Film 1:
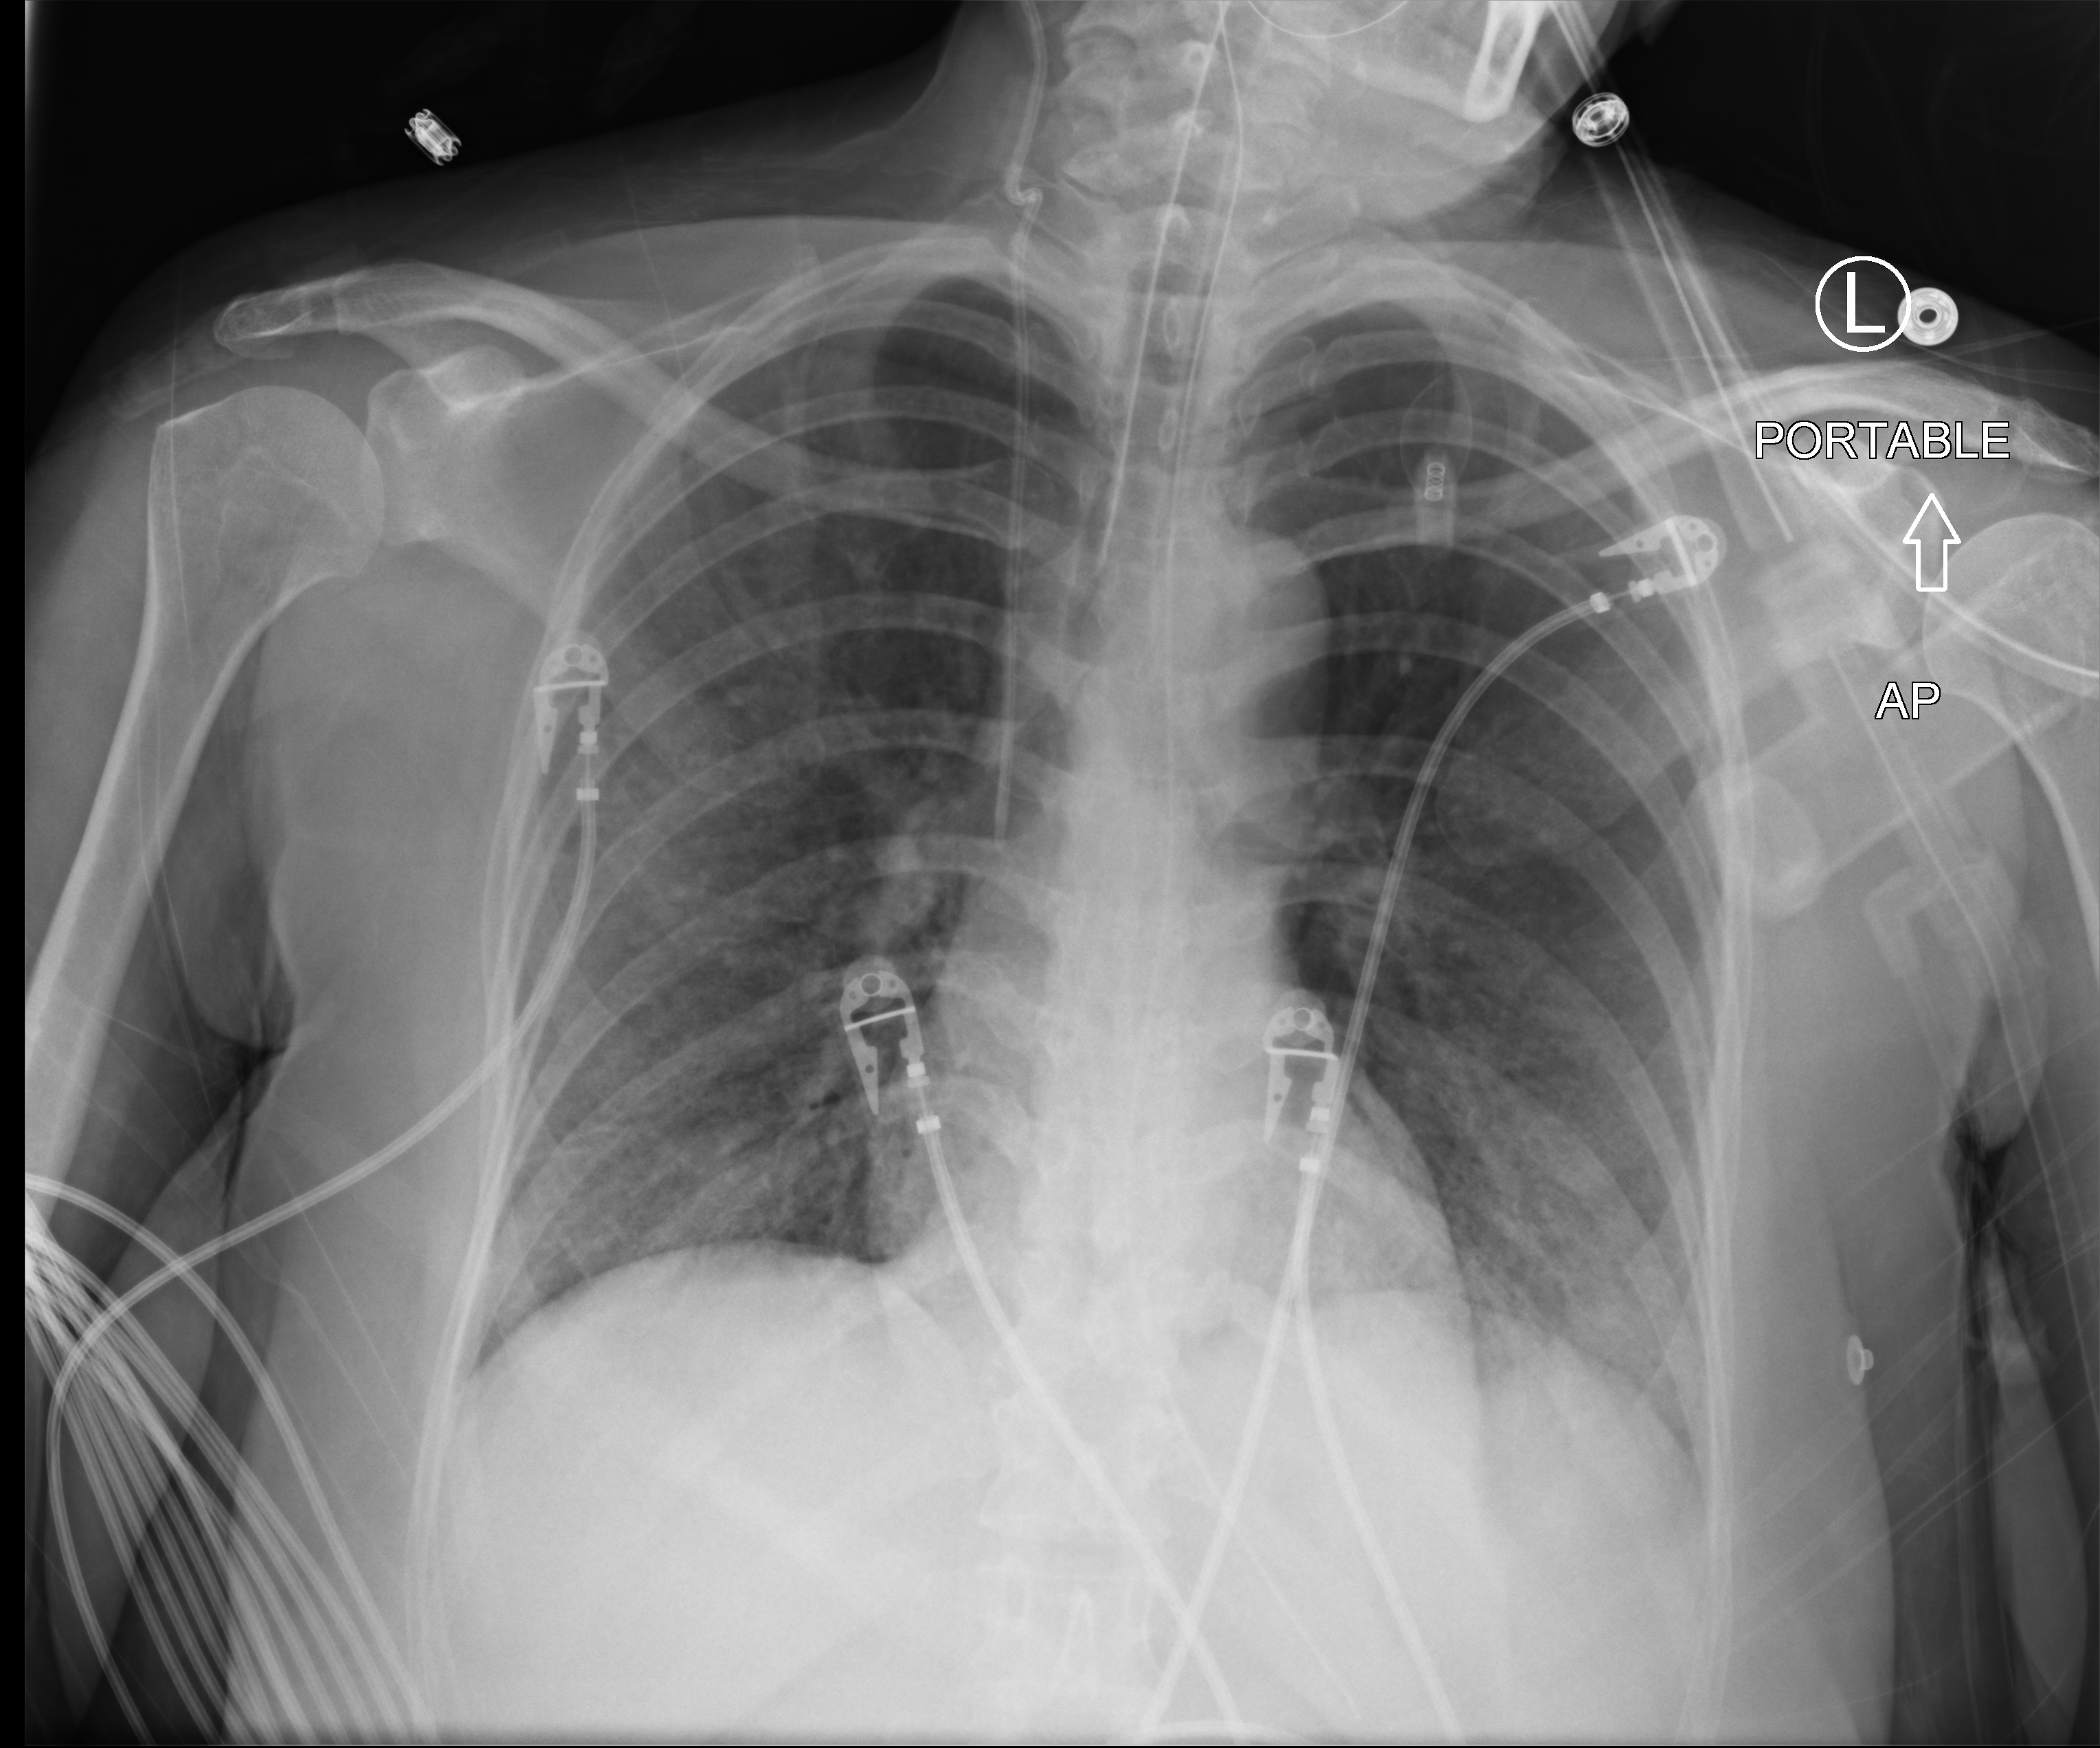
Chest X-ray, frontal view.
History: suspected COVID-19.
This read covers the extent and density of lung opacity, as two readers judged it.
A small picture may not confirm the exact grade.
Right lung: ground-glass opacity, involving 25–50%. Left lung: ground-glass opacity, involving 25–50%.
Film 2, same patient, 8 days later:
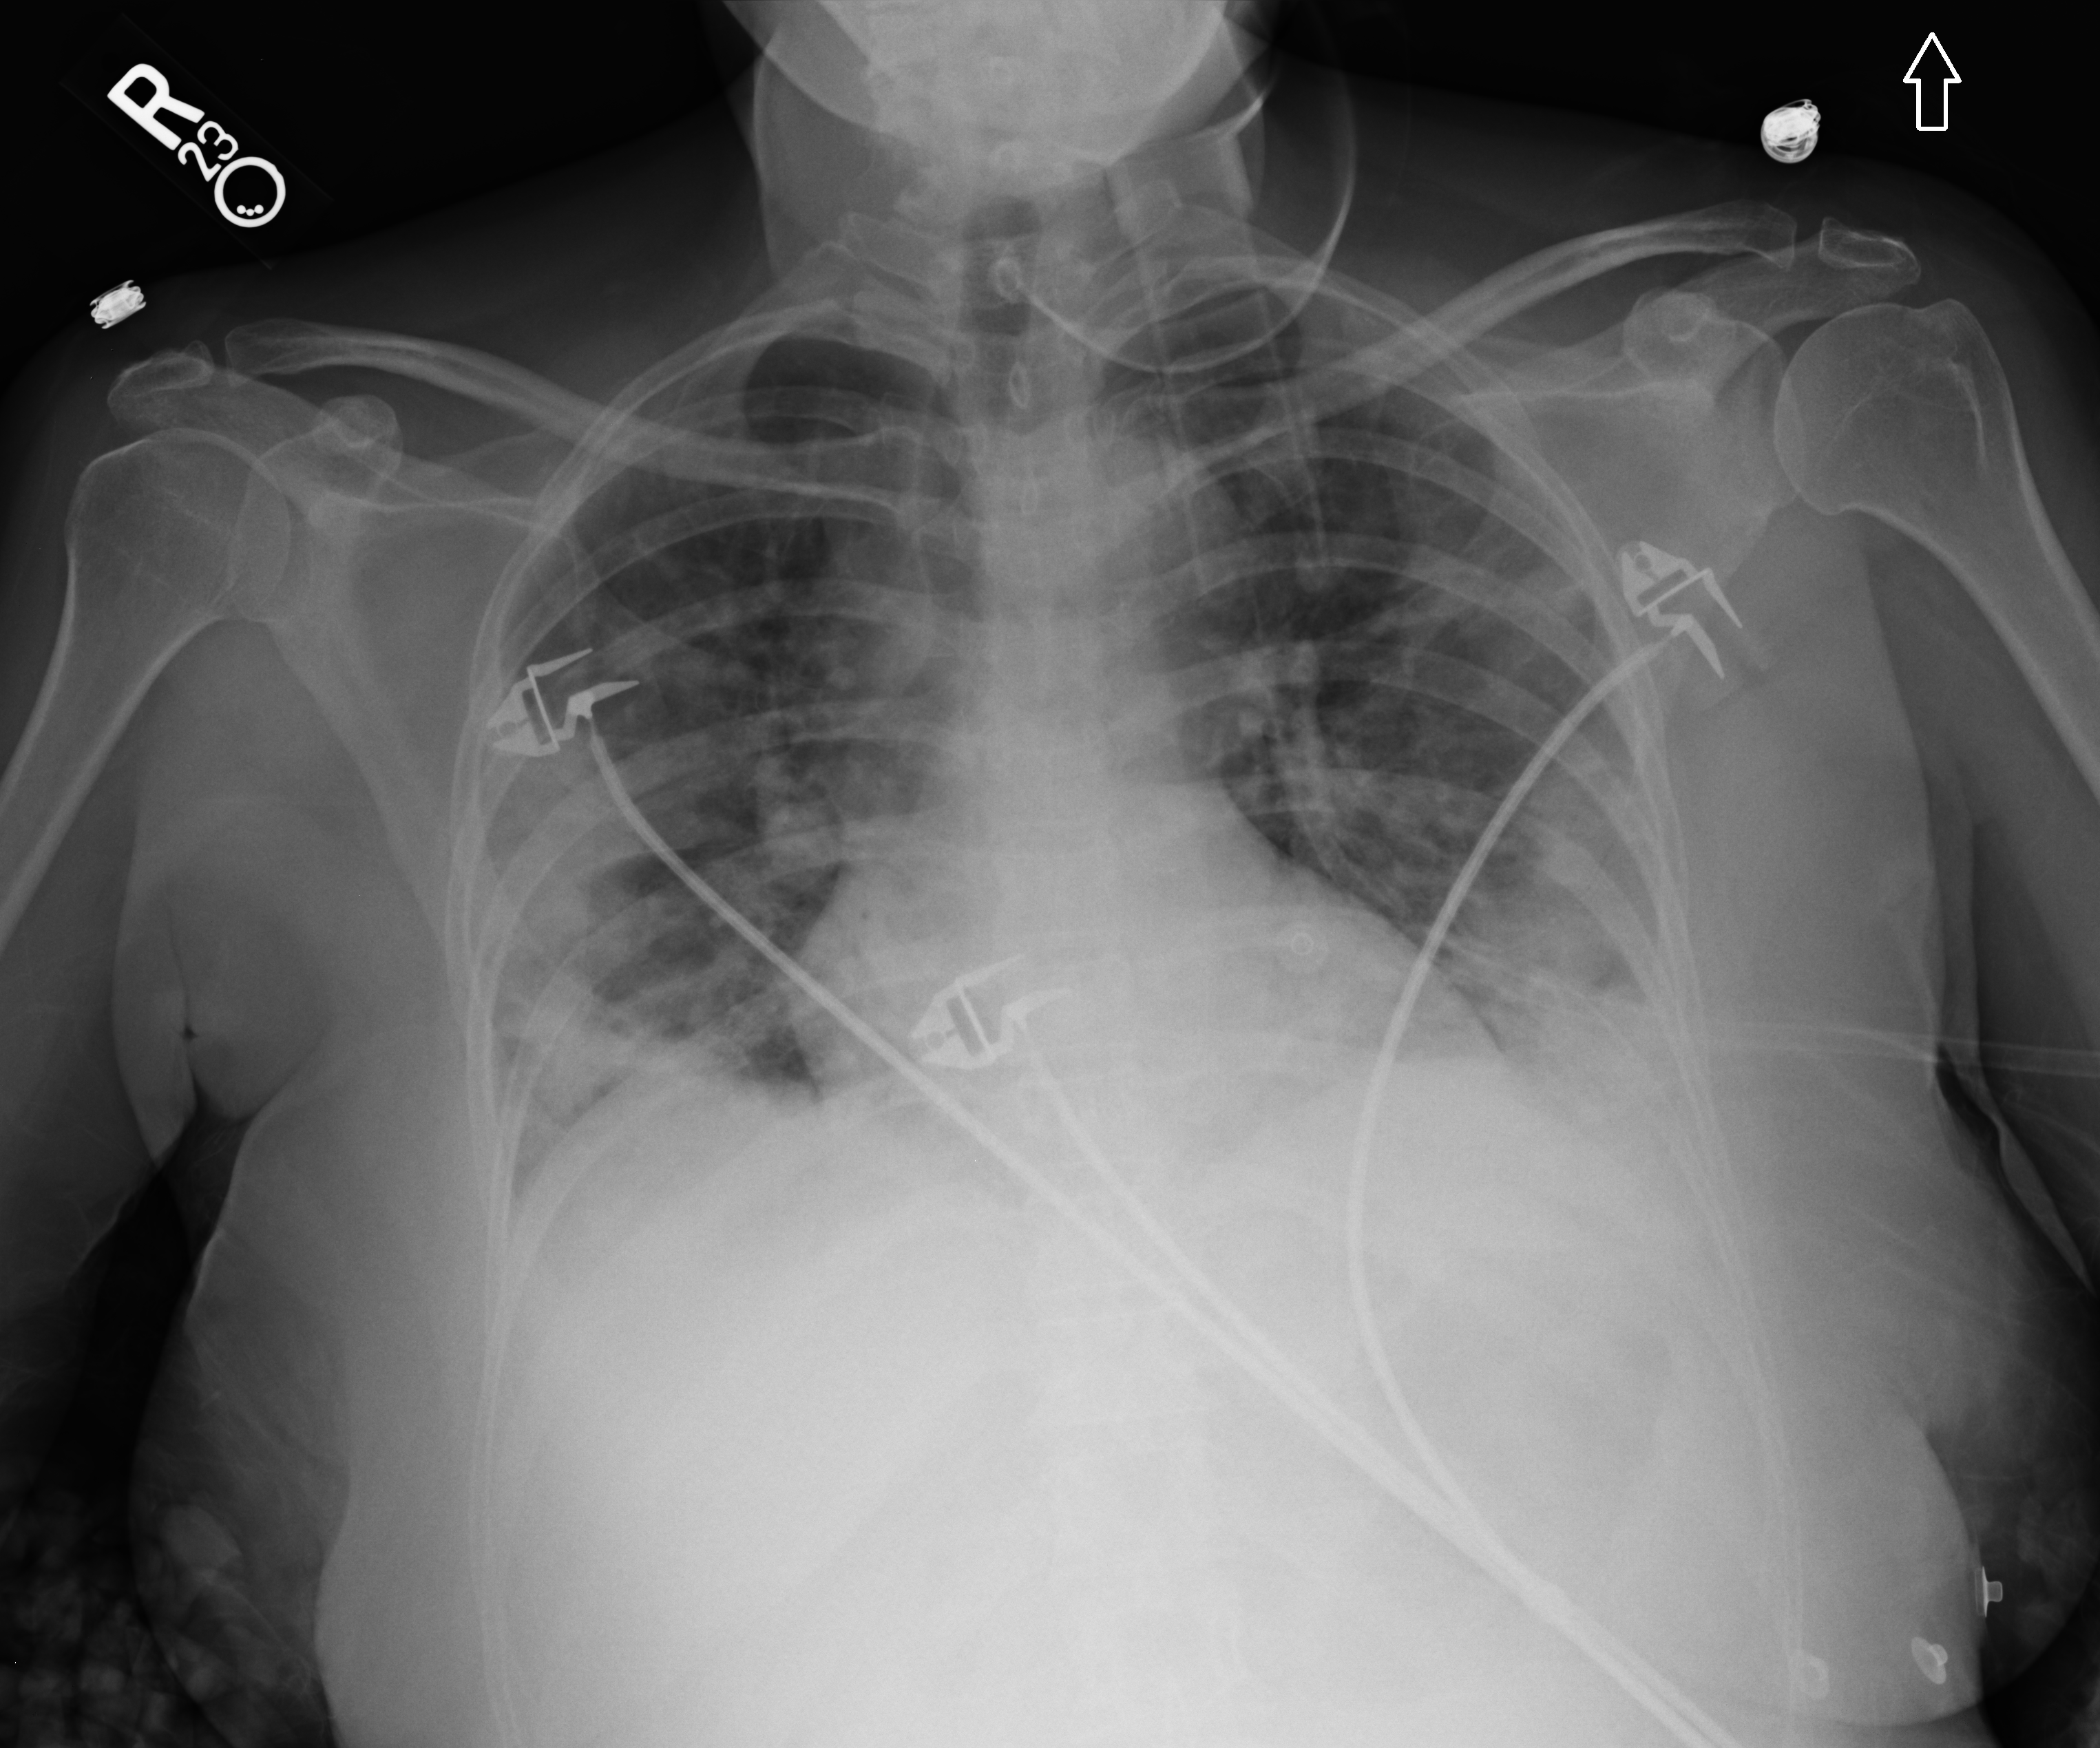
Right lung: mixed opacity, mostly ground-glass, involving 51–75%. Left lung: mixed opacity, mostly ground-glass, involving 51–75%.
From the first film to the last, mean total extent rose from 4 to 6 of 8.